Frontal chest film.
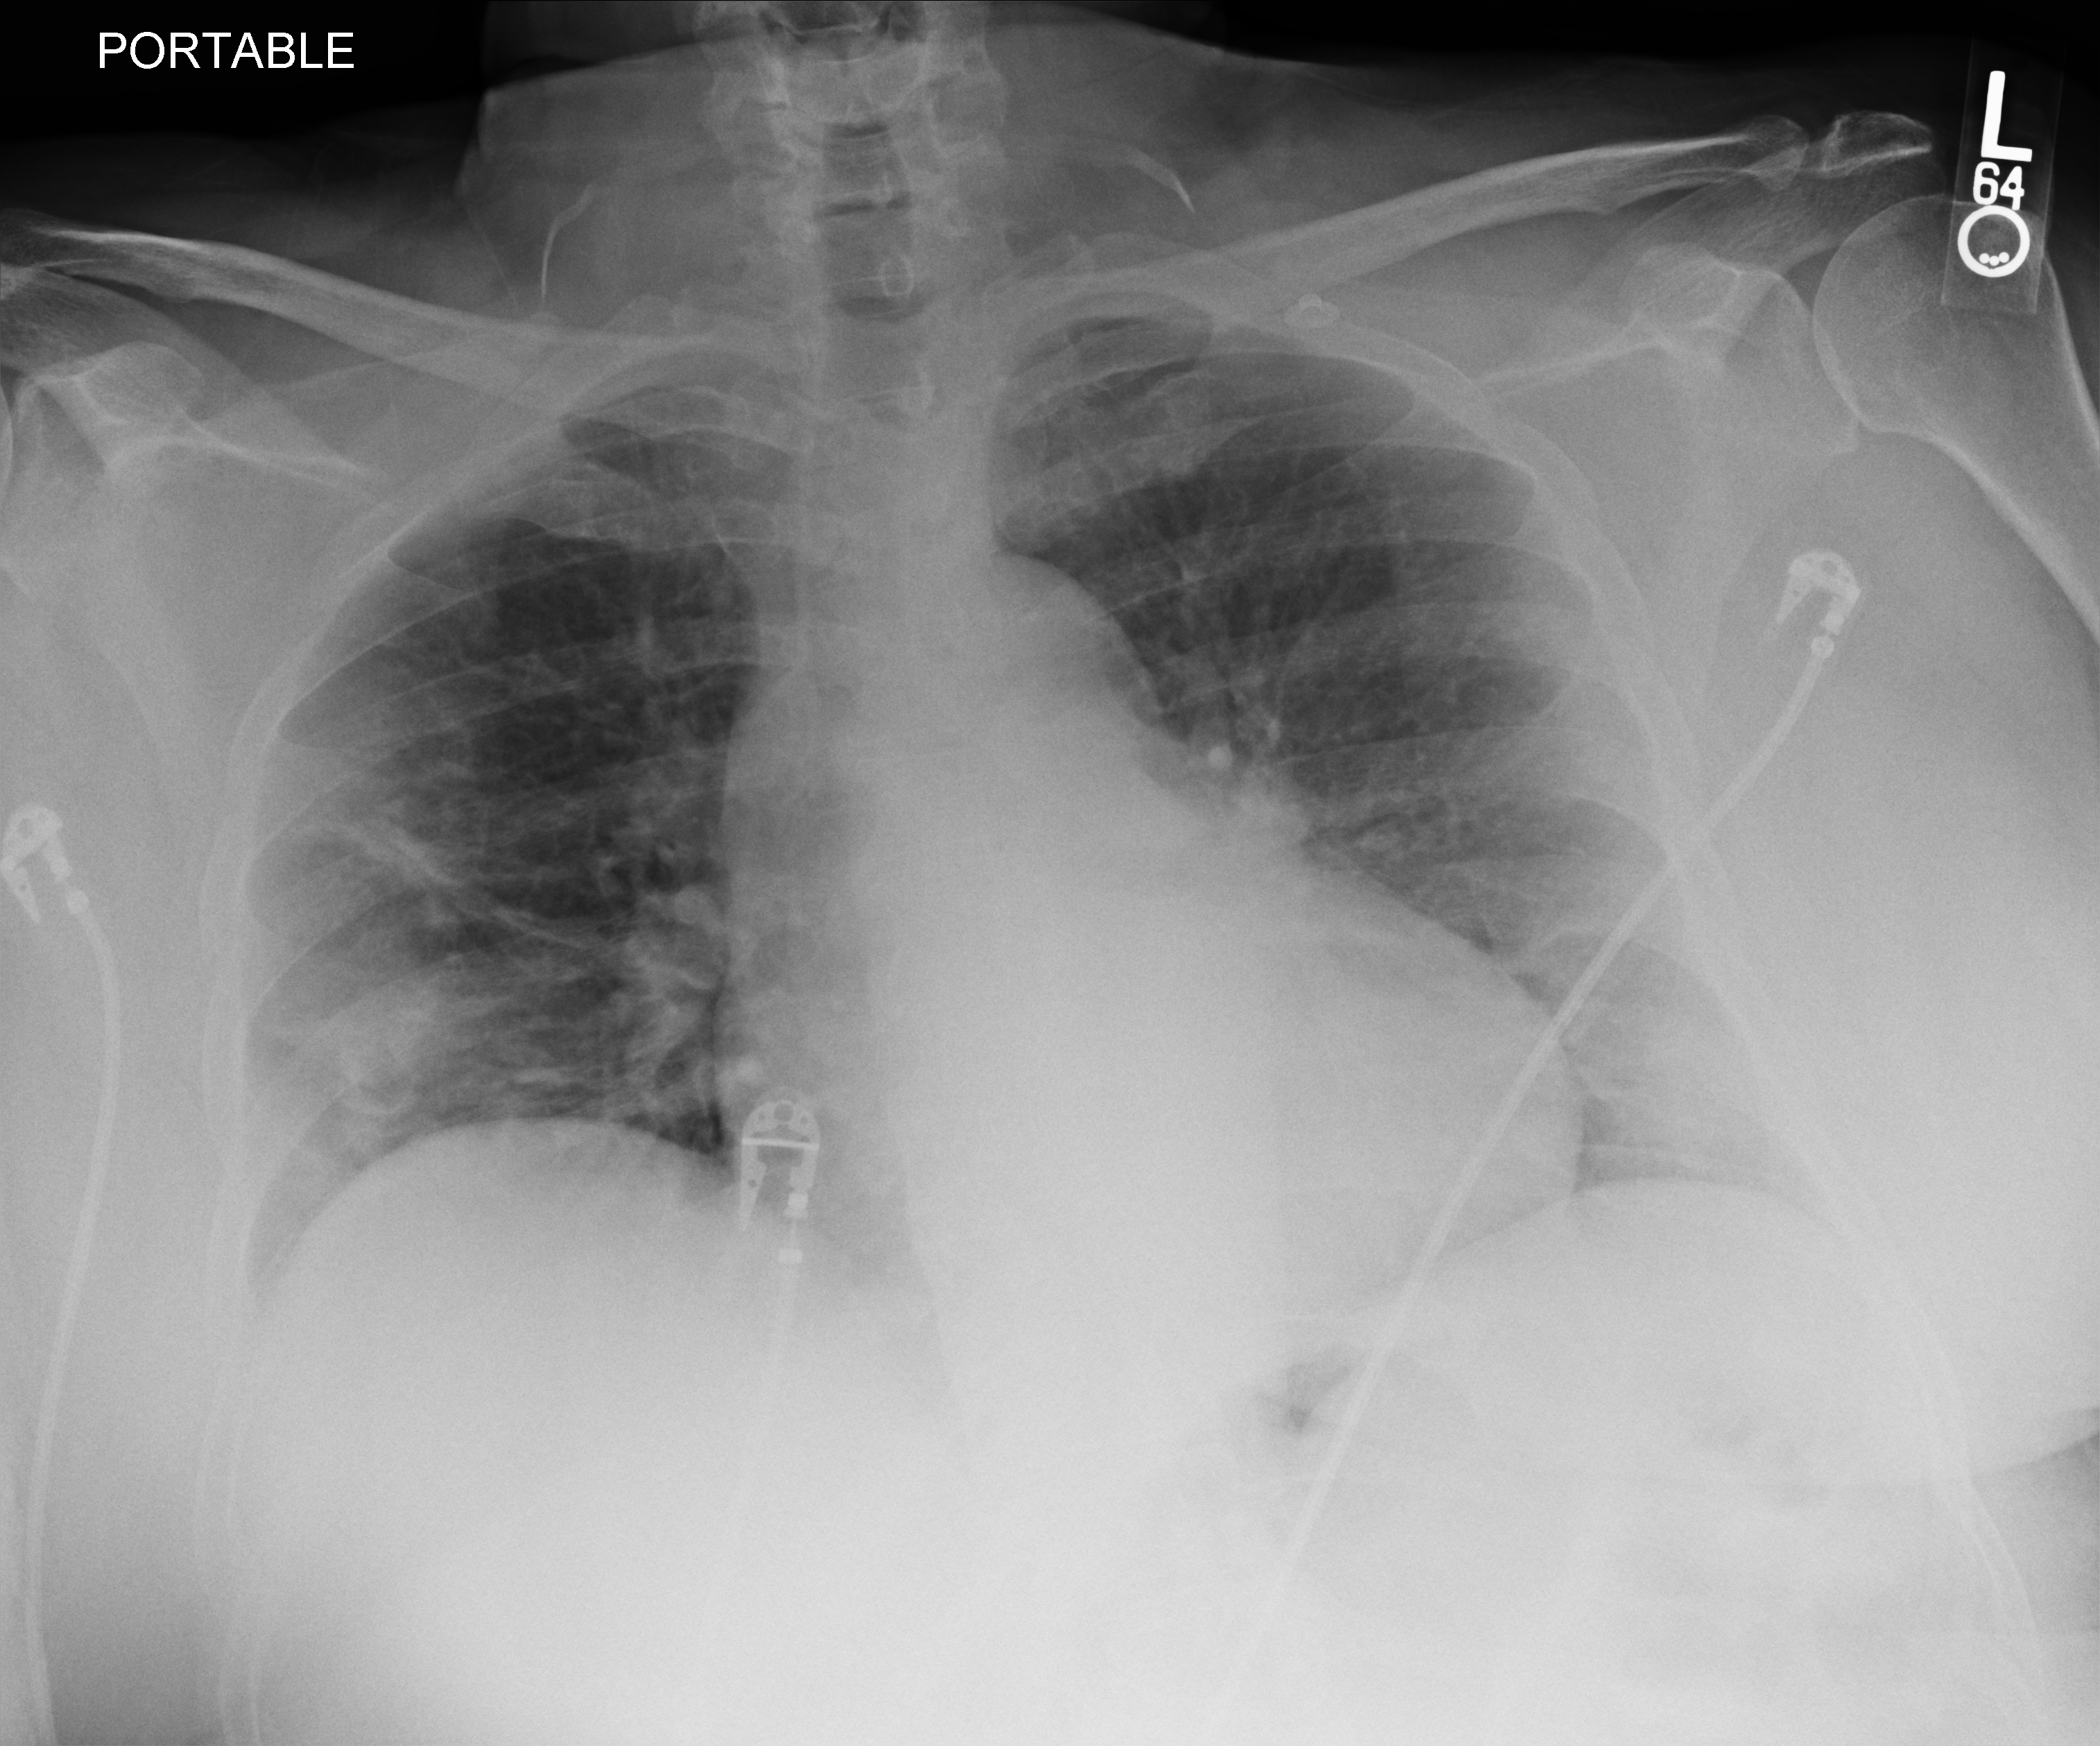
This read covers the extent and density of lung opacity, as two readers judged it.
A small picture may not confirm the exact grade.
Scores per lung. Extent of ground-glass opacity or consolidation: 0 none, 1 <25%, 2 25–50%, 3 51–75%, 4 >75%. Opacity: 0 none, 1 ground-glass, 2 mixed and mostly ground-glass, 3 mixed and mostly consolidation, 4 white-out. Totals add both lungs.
Reader 1: extent right 3, left 3 (total 6); opacity right 2, left 1 (total 3).
Reader 2: extent right 3, left 3 (total 6); opacity right 2, left 1 (total 3).